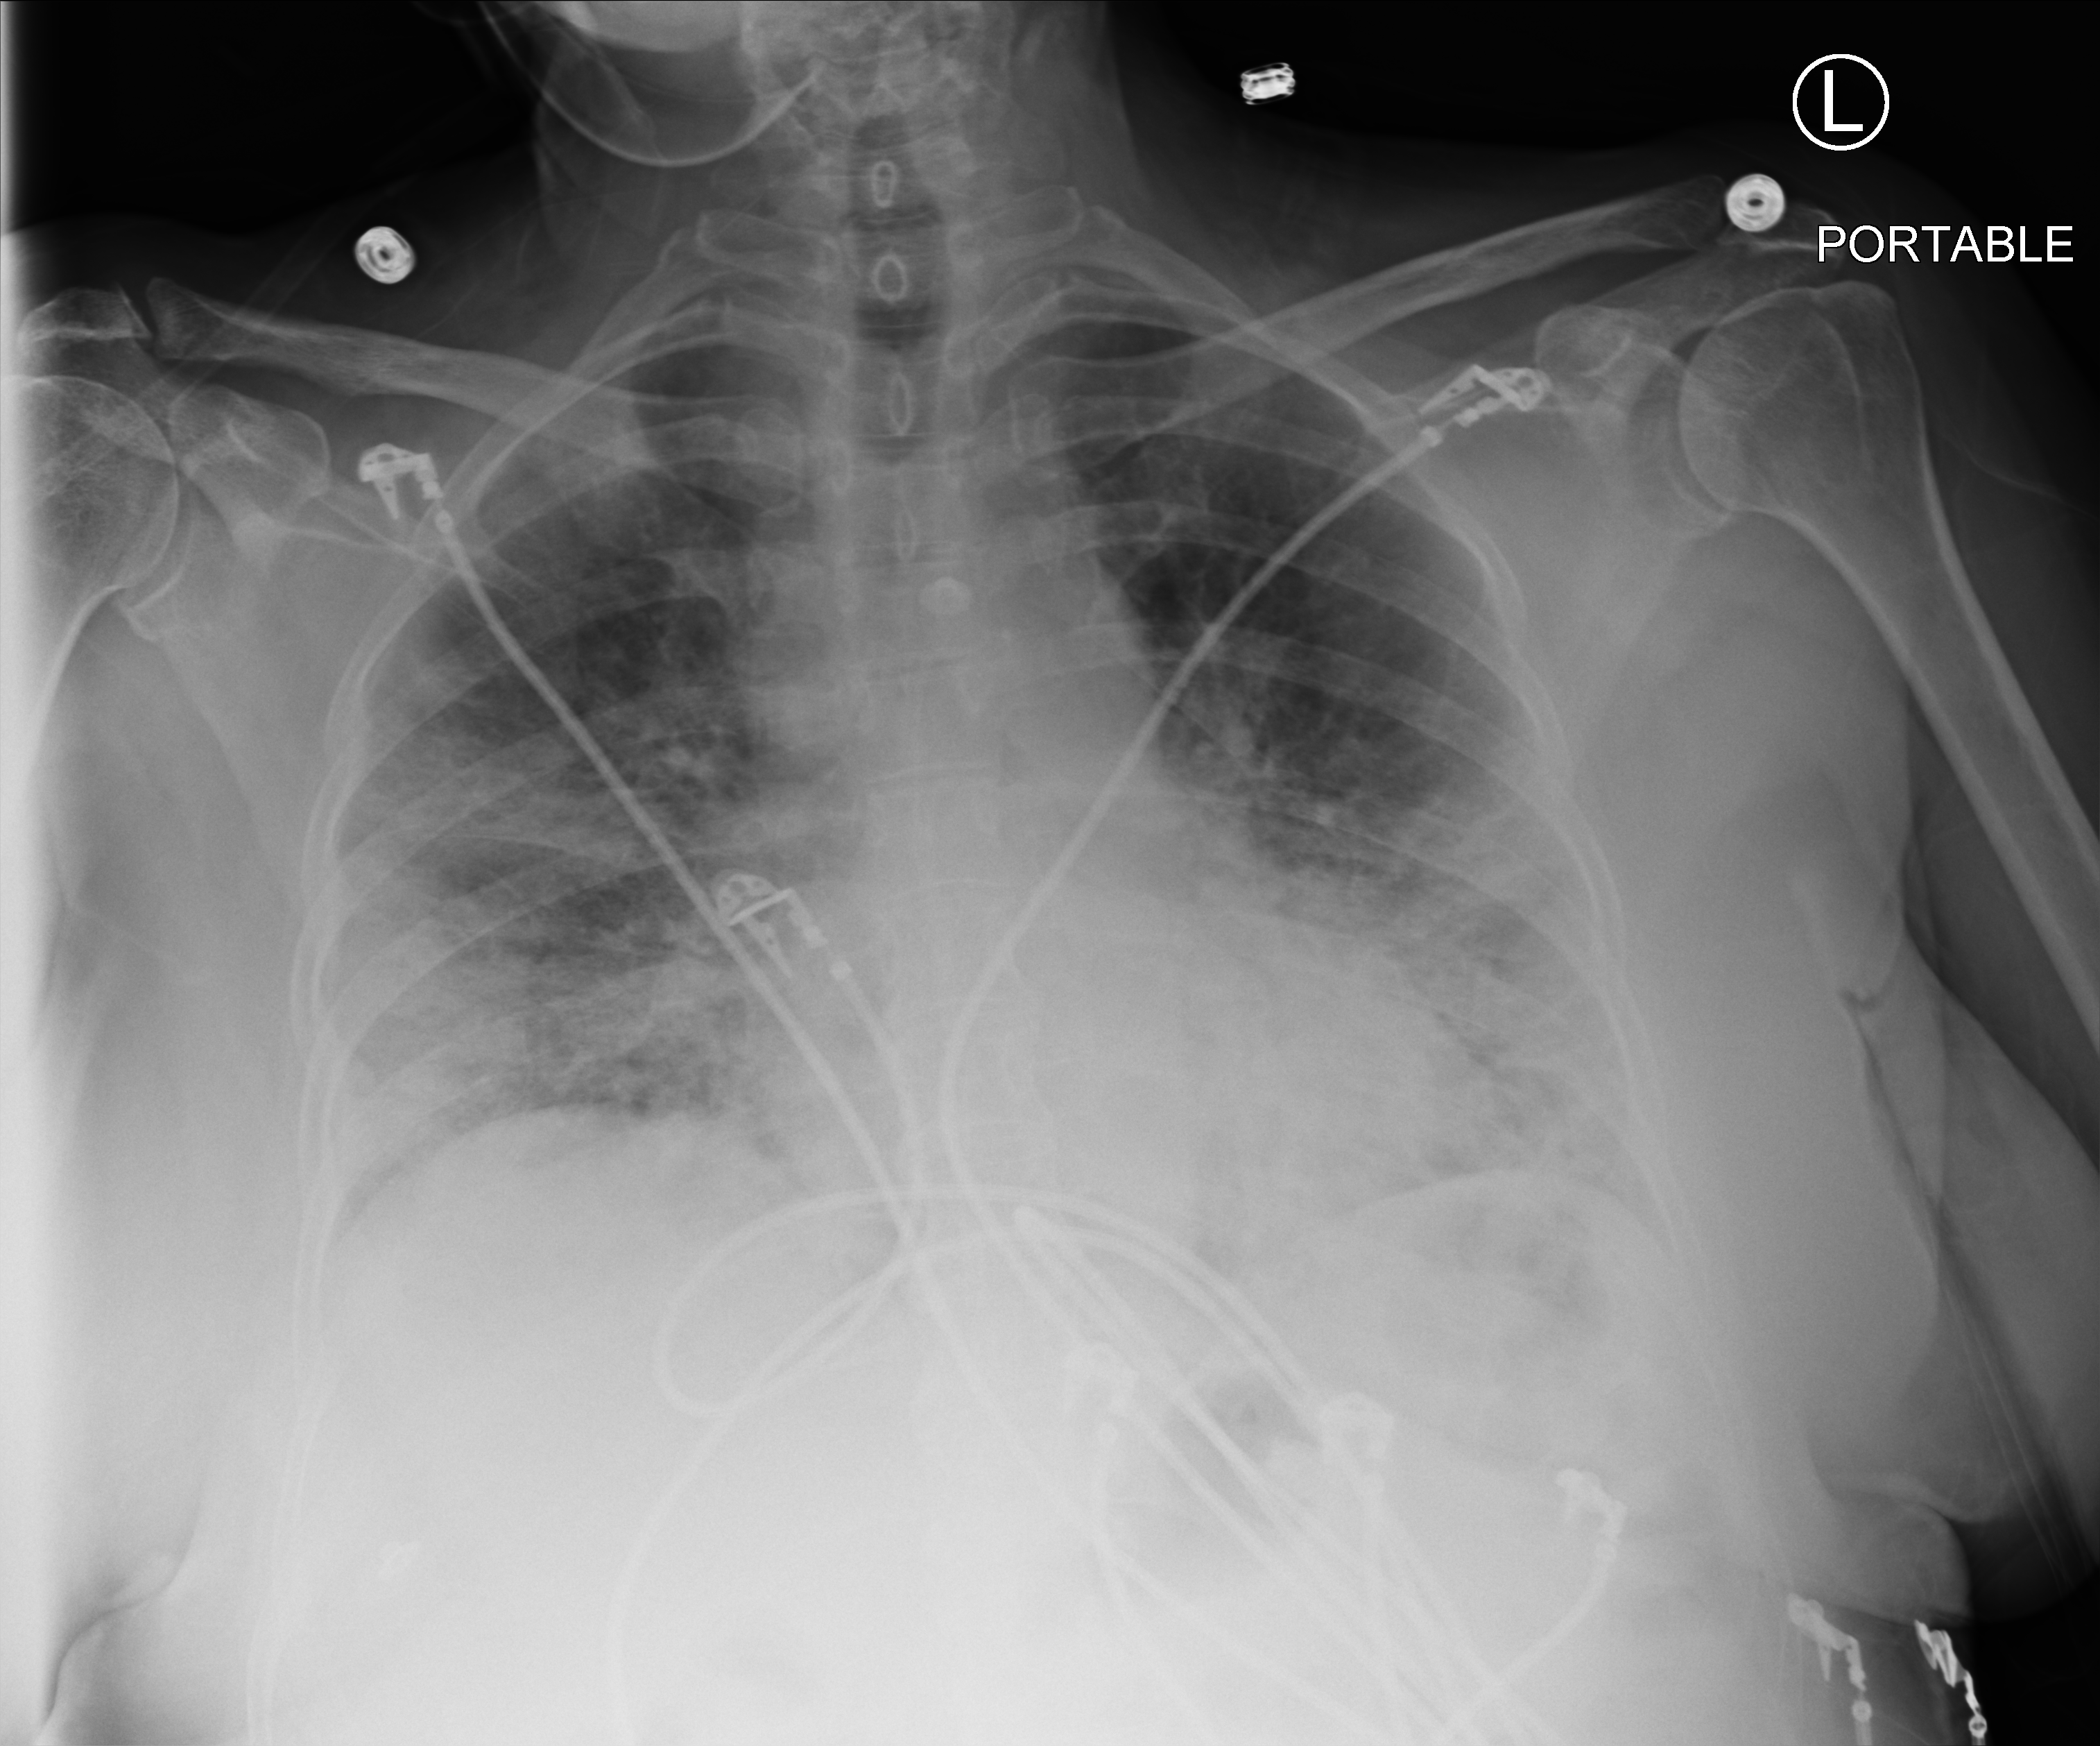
Frontal chest film.
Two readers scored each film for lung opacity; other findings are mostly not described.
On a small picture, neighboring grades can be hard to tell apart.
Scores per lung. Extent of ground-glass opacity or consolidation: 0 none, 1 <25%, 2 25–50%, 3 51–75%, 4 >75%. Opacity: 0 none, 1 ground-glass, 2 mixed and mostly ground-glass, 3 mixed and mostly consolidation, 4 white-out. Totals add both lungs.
Reader 1: extent right 3, left 2 (total 5); opacity right 1, left 3 (total 4).
Reader 2: extent right 4, left 3 (total 7); opacity right 2, left 3 (total 5).